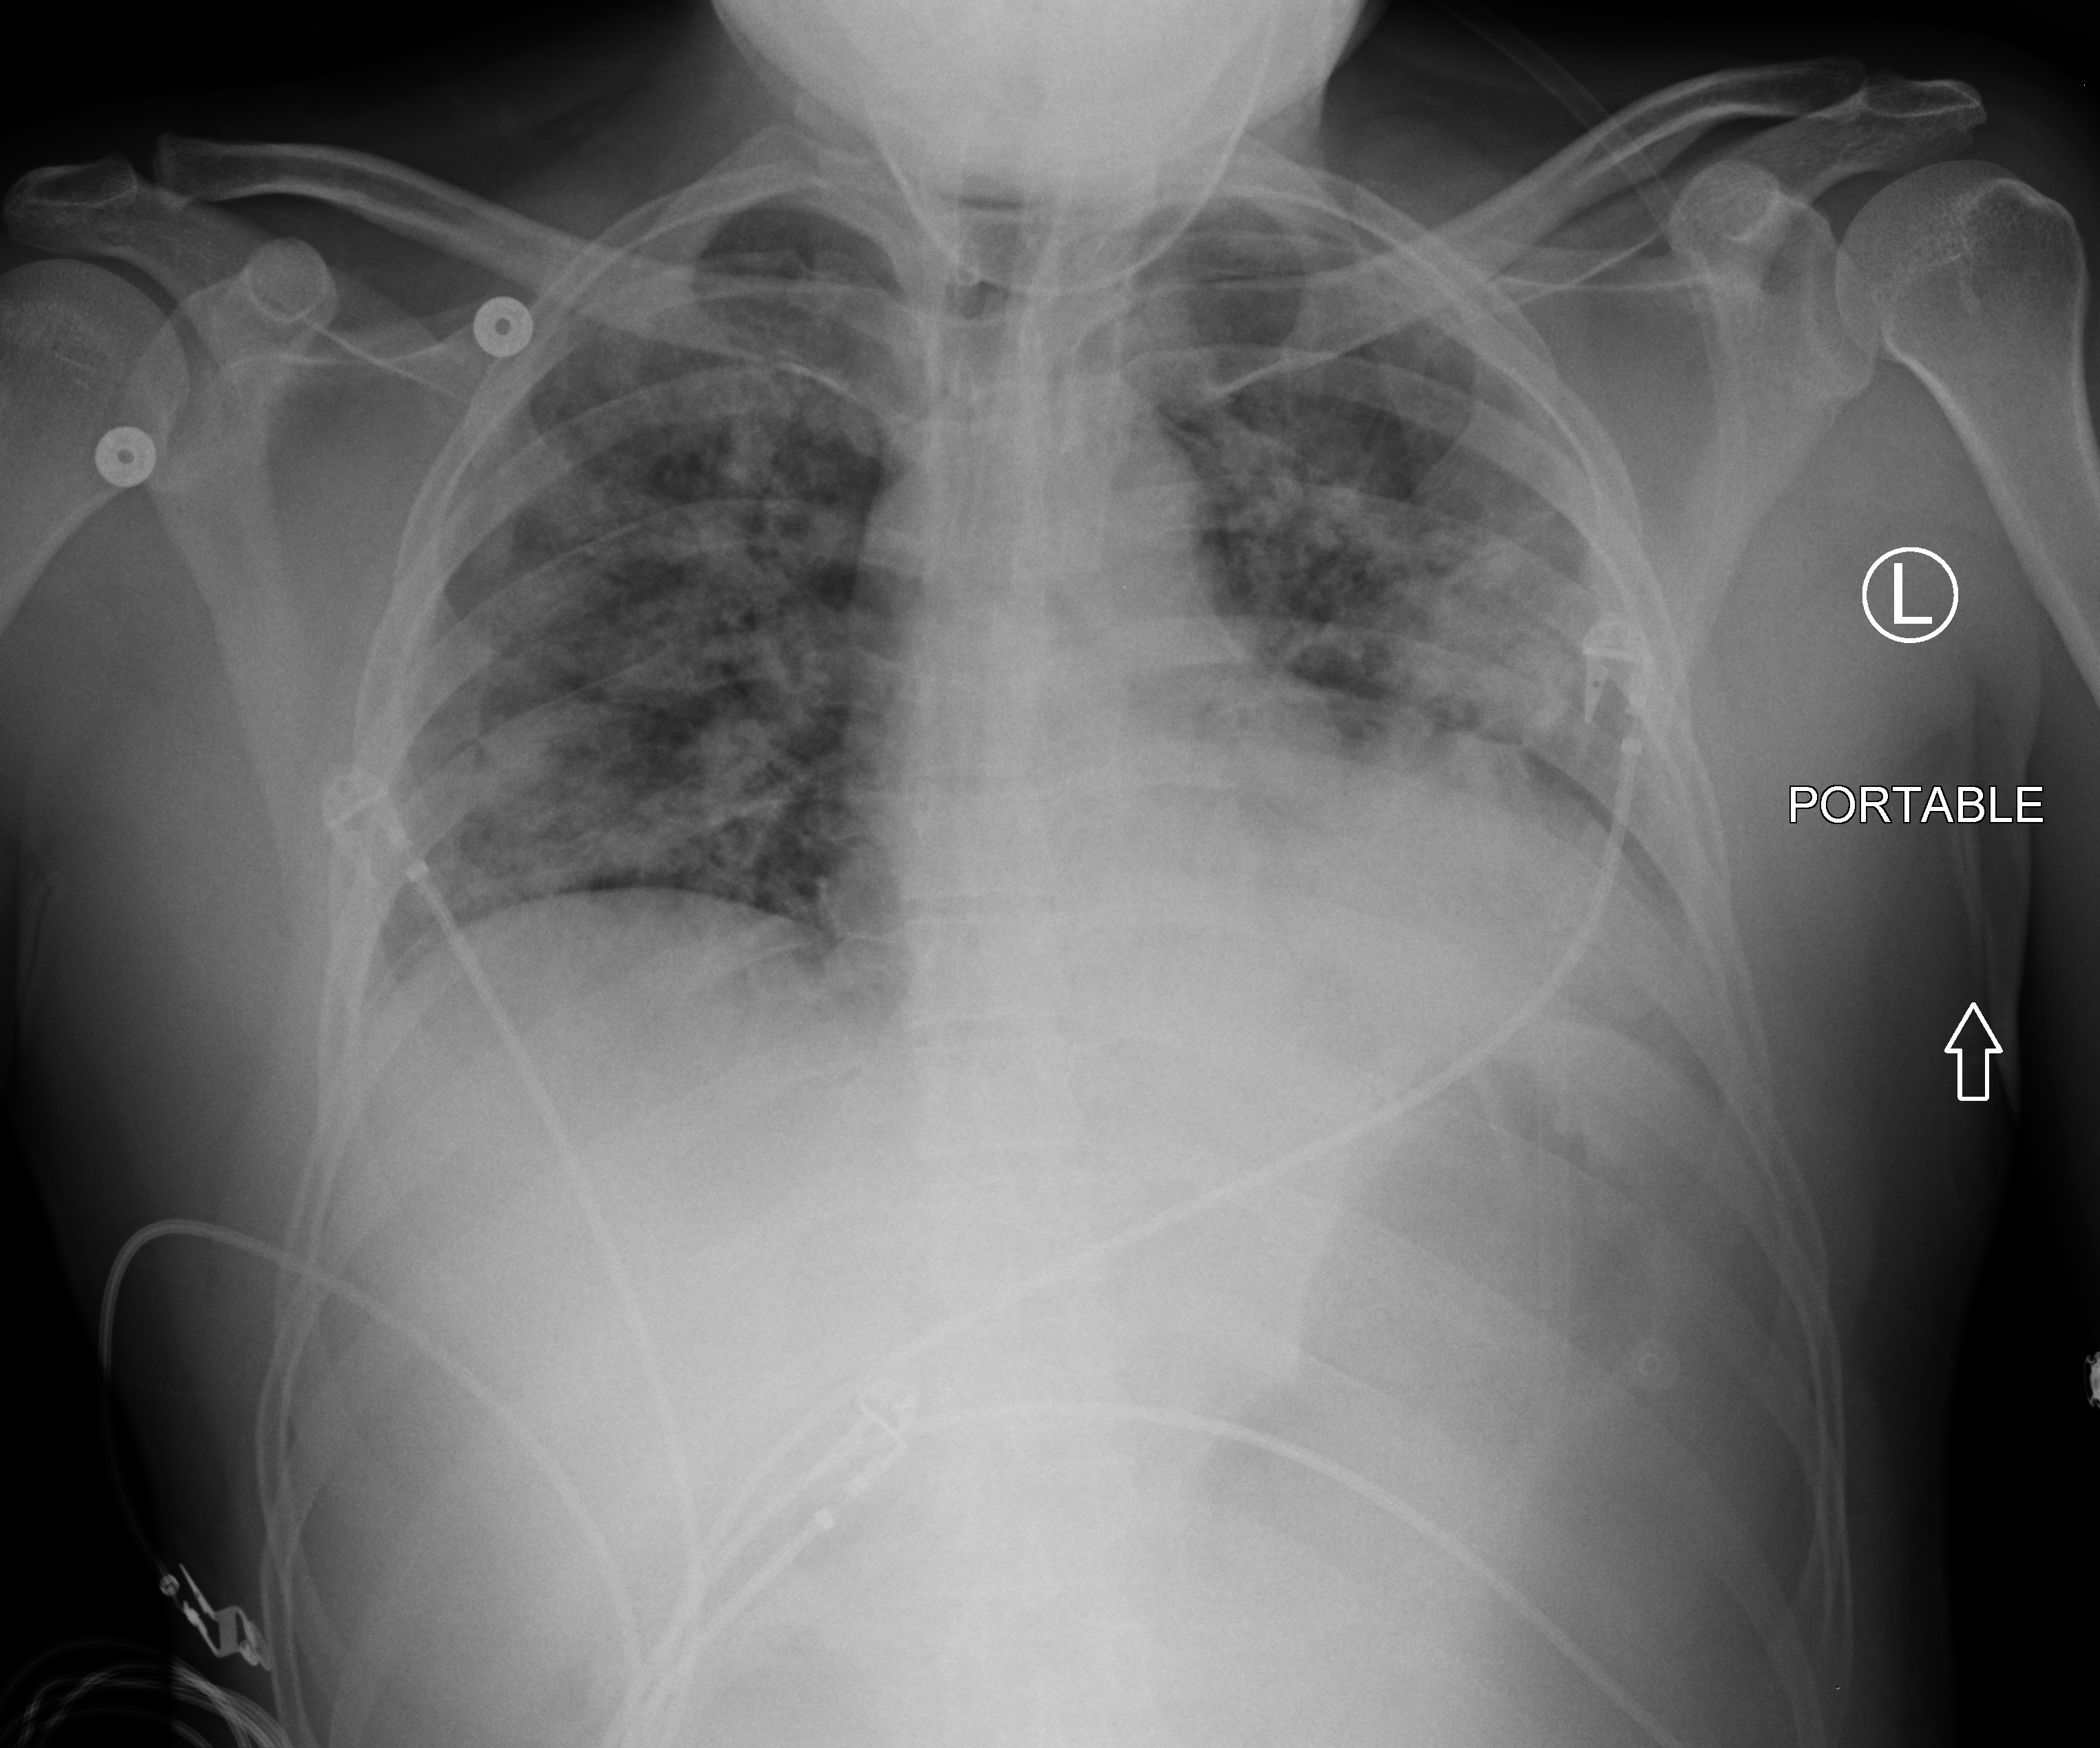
Frontal chest film.
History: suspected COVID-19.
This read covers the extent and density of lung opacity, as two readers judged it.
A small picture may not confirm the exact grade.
Right lung: one reader saw ground-glass opacity, involving over 75%; the other saw mixed opacity, mostly ground-glass, involving 51–75%. Left lung: mixed opacity, mostly consolidation, involving 51–75%.